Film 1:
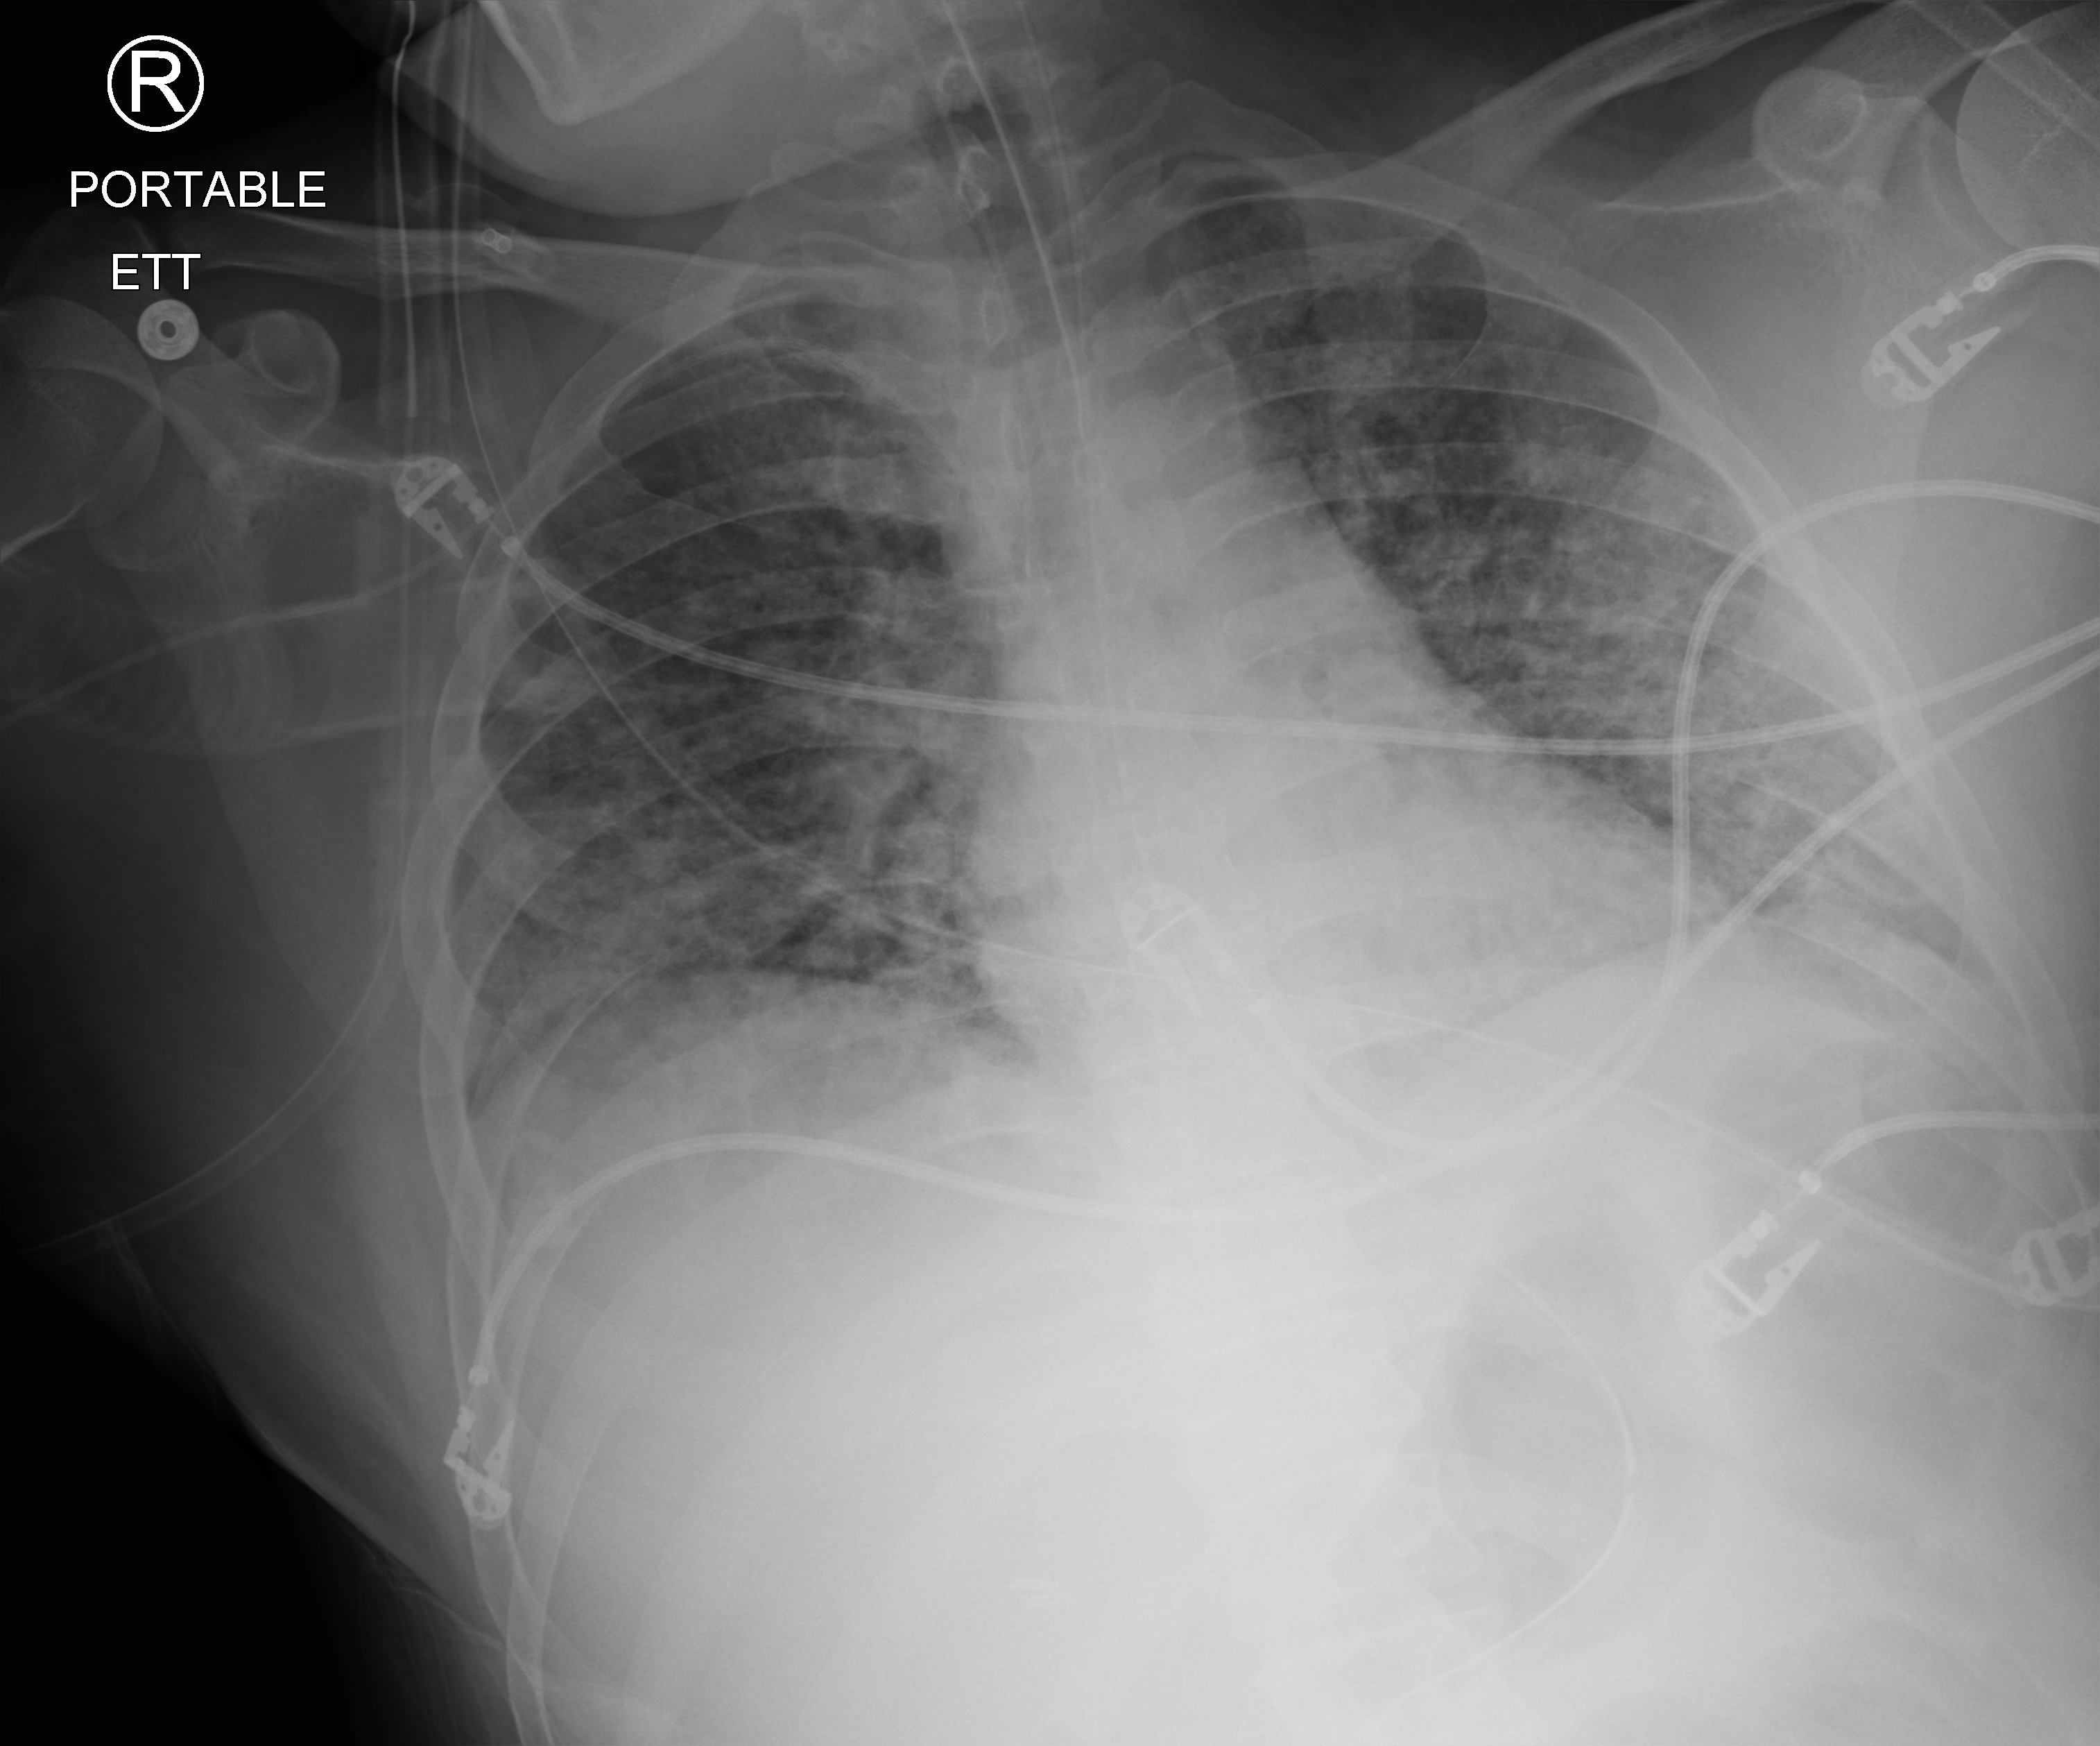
Frontal chest film.
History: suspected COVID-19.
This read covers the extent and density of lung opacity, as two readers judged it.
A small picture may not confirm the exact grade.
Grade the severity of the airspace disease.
Right lung: one reader saw mixed opacity, mostly ground-glass, involving over 75%; the other saw mixed opacity, mostly consolidation, involving over 75%. Left lung: one reader saw mixed opacity, mostly ground-glass, involving over 75%; the other saw mixed opacity, mostly consolidation, involving over 75%.
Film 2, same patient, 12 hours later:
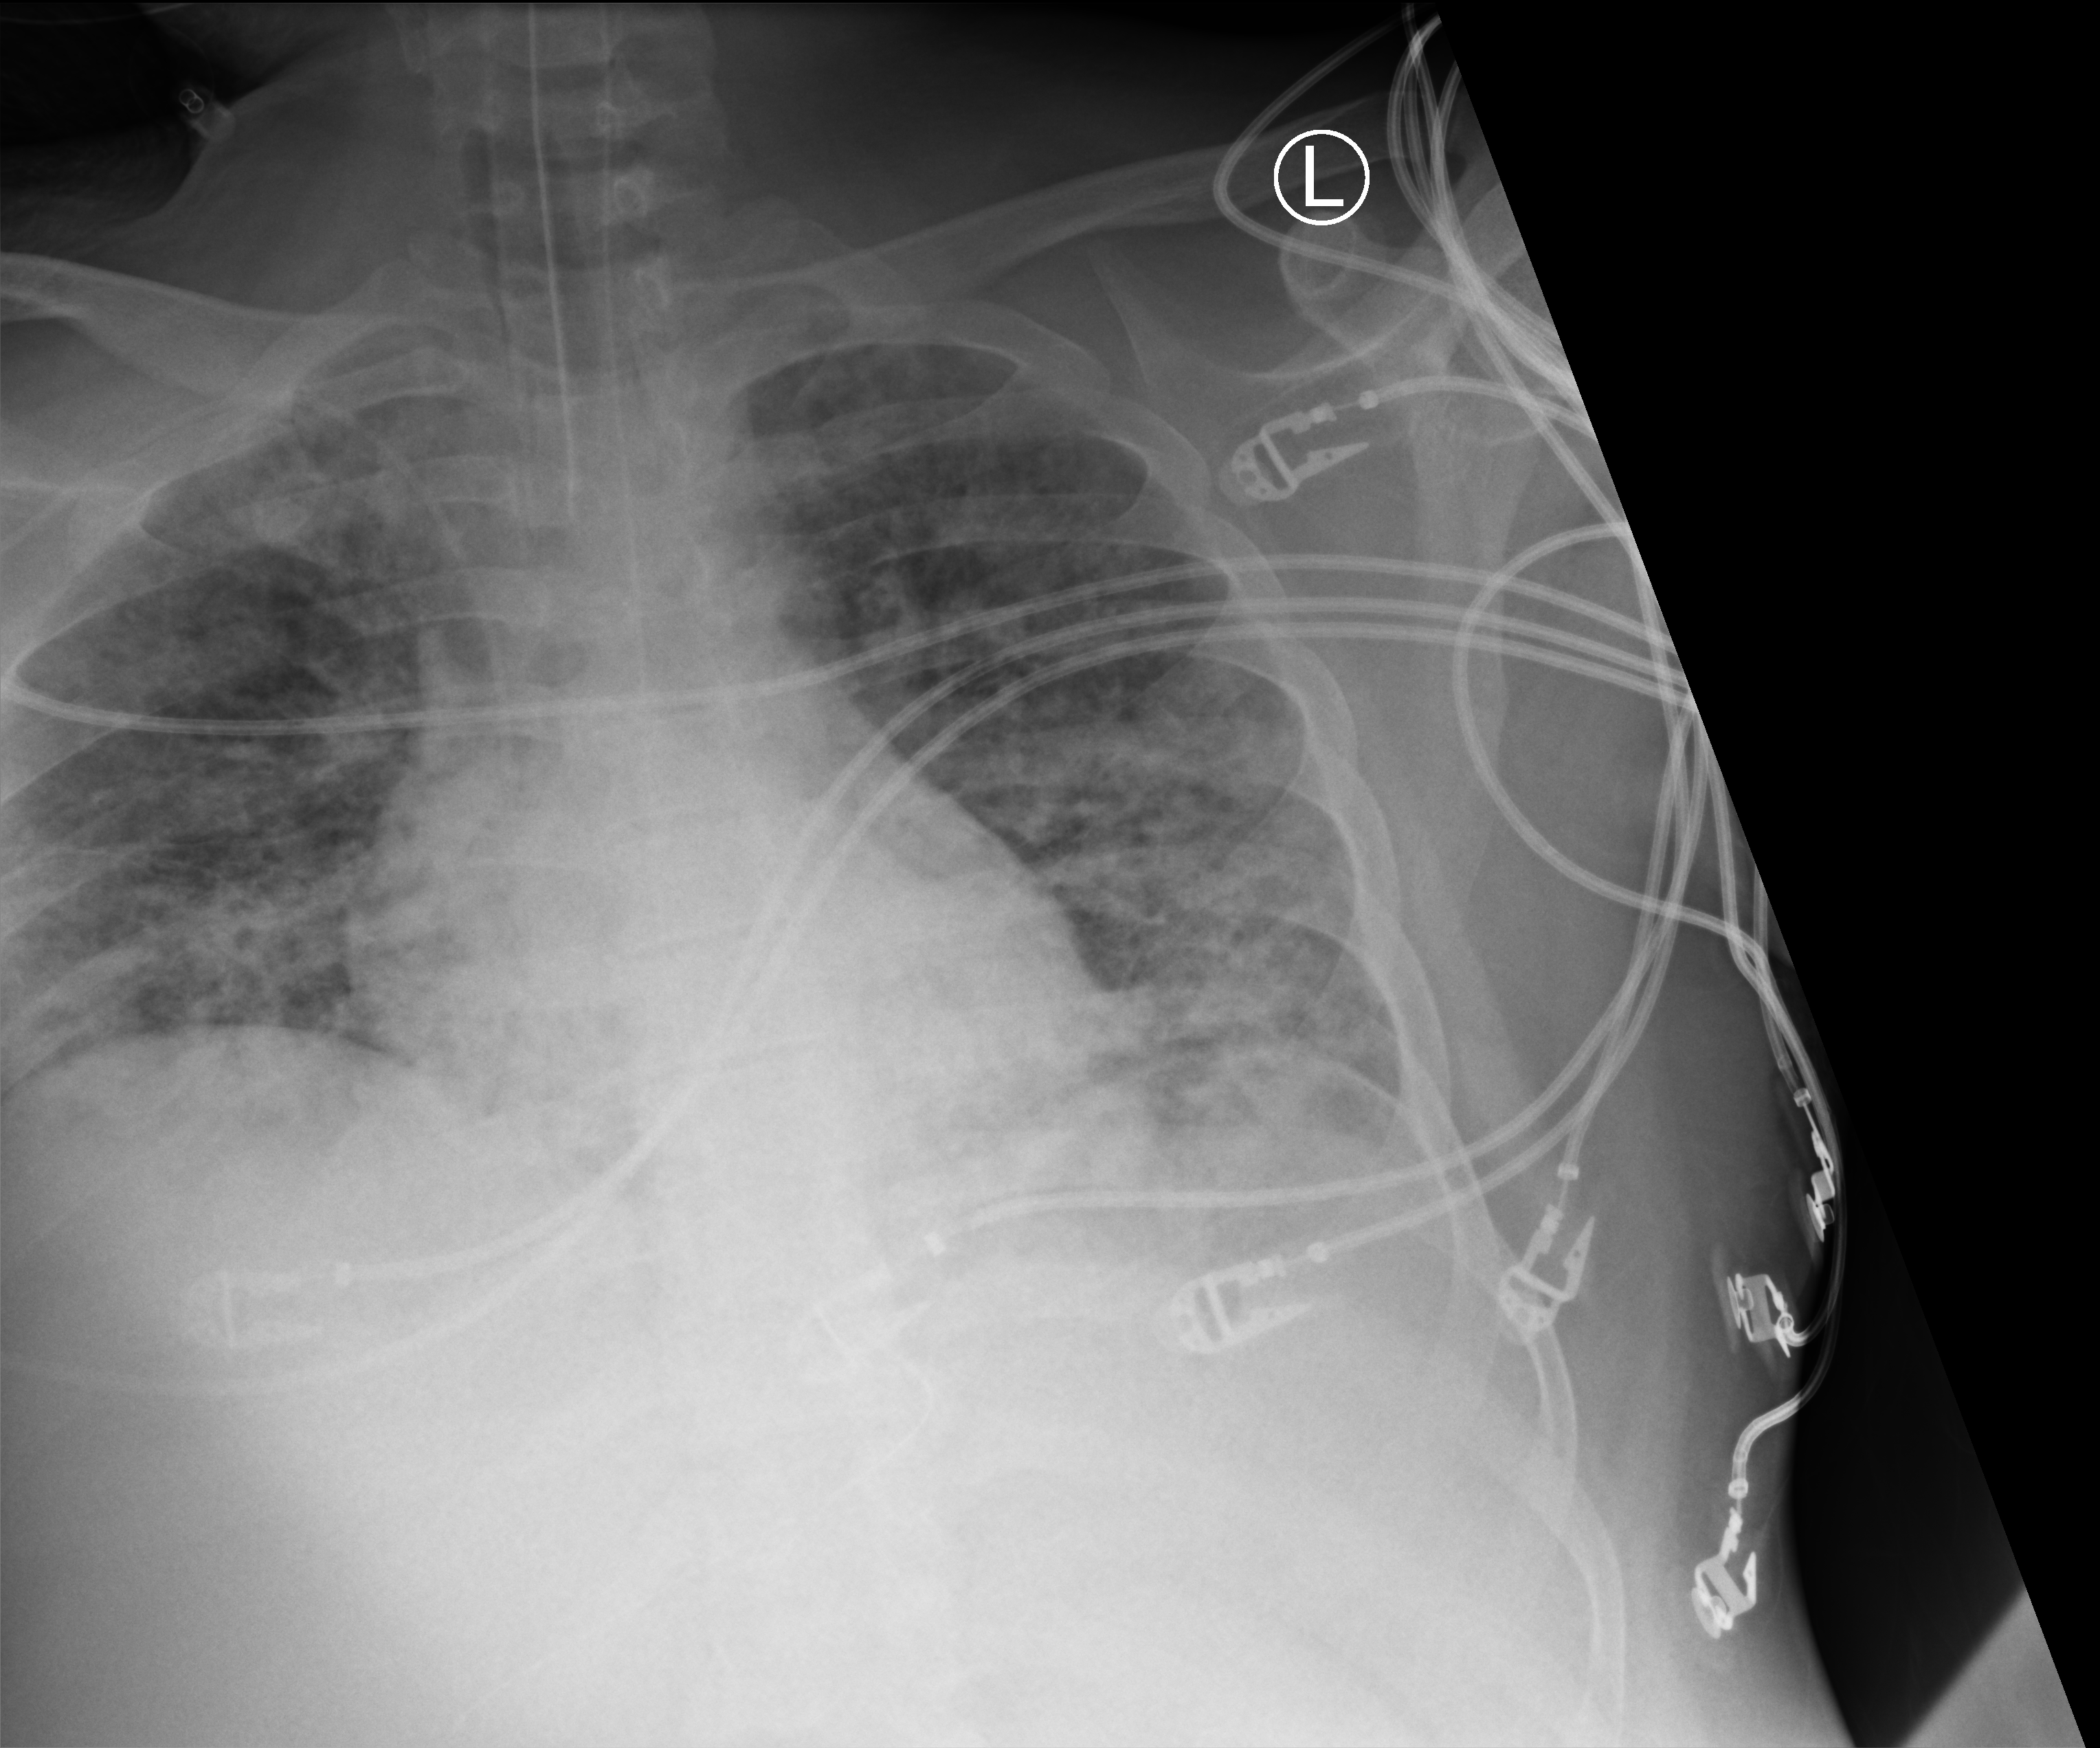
Right lung: one reader saw mixed opacity, mostly ground-glass, involving over 75%; the other saw mixed opacity, mostly consolidation, involving over 75%. Left lung: one reader saw mixed opacity, mostly ground-glass, involving over 75%; the other saw mixed opacity, mostly consolidation, involving over 75%.
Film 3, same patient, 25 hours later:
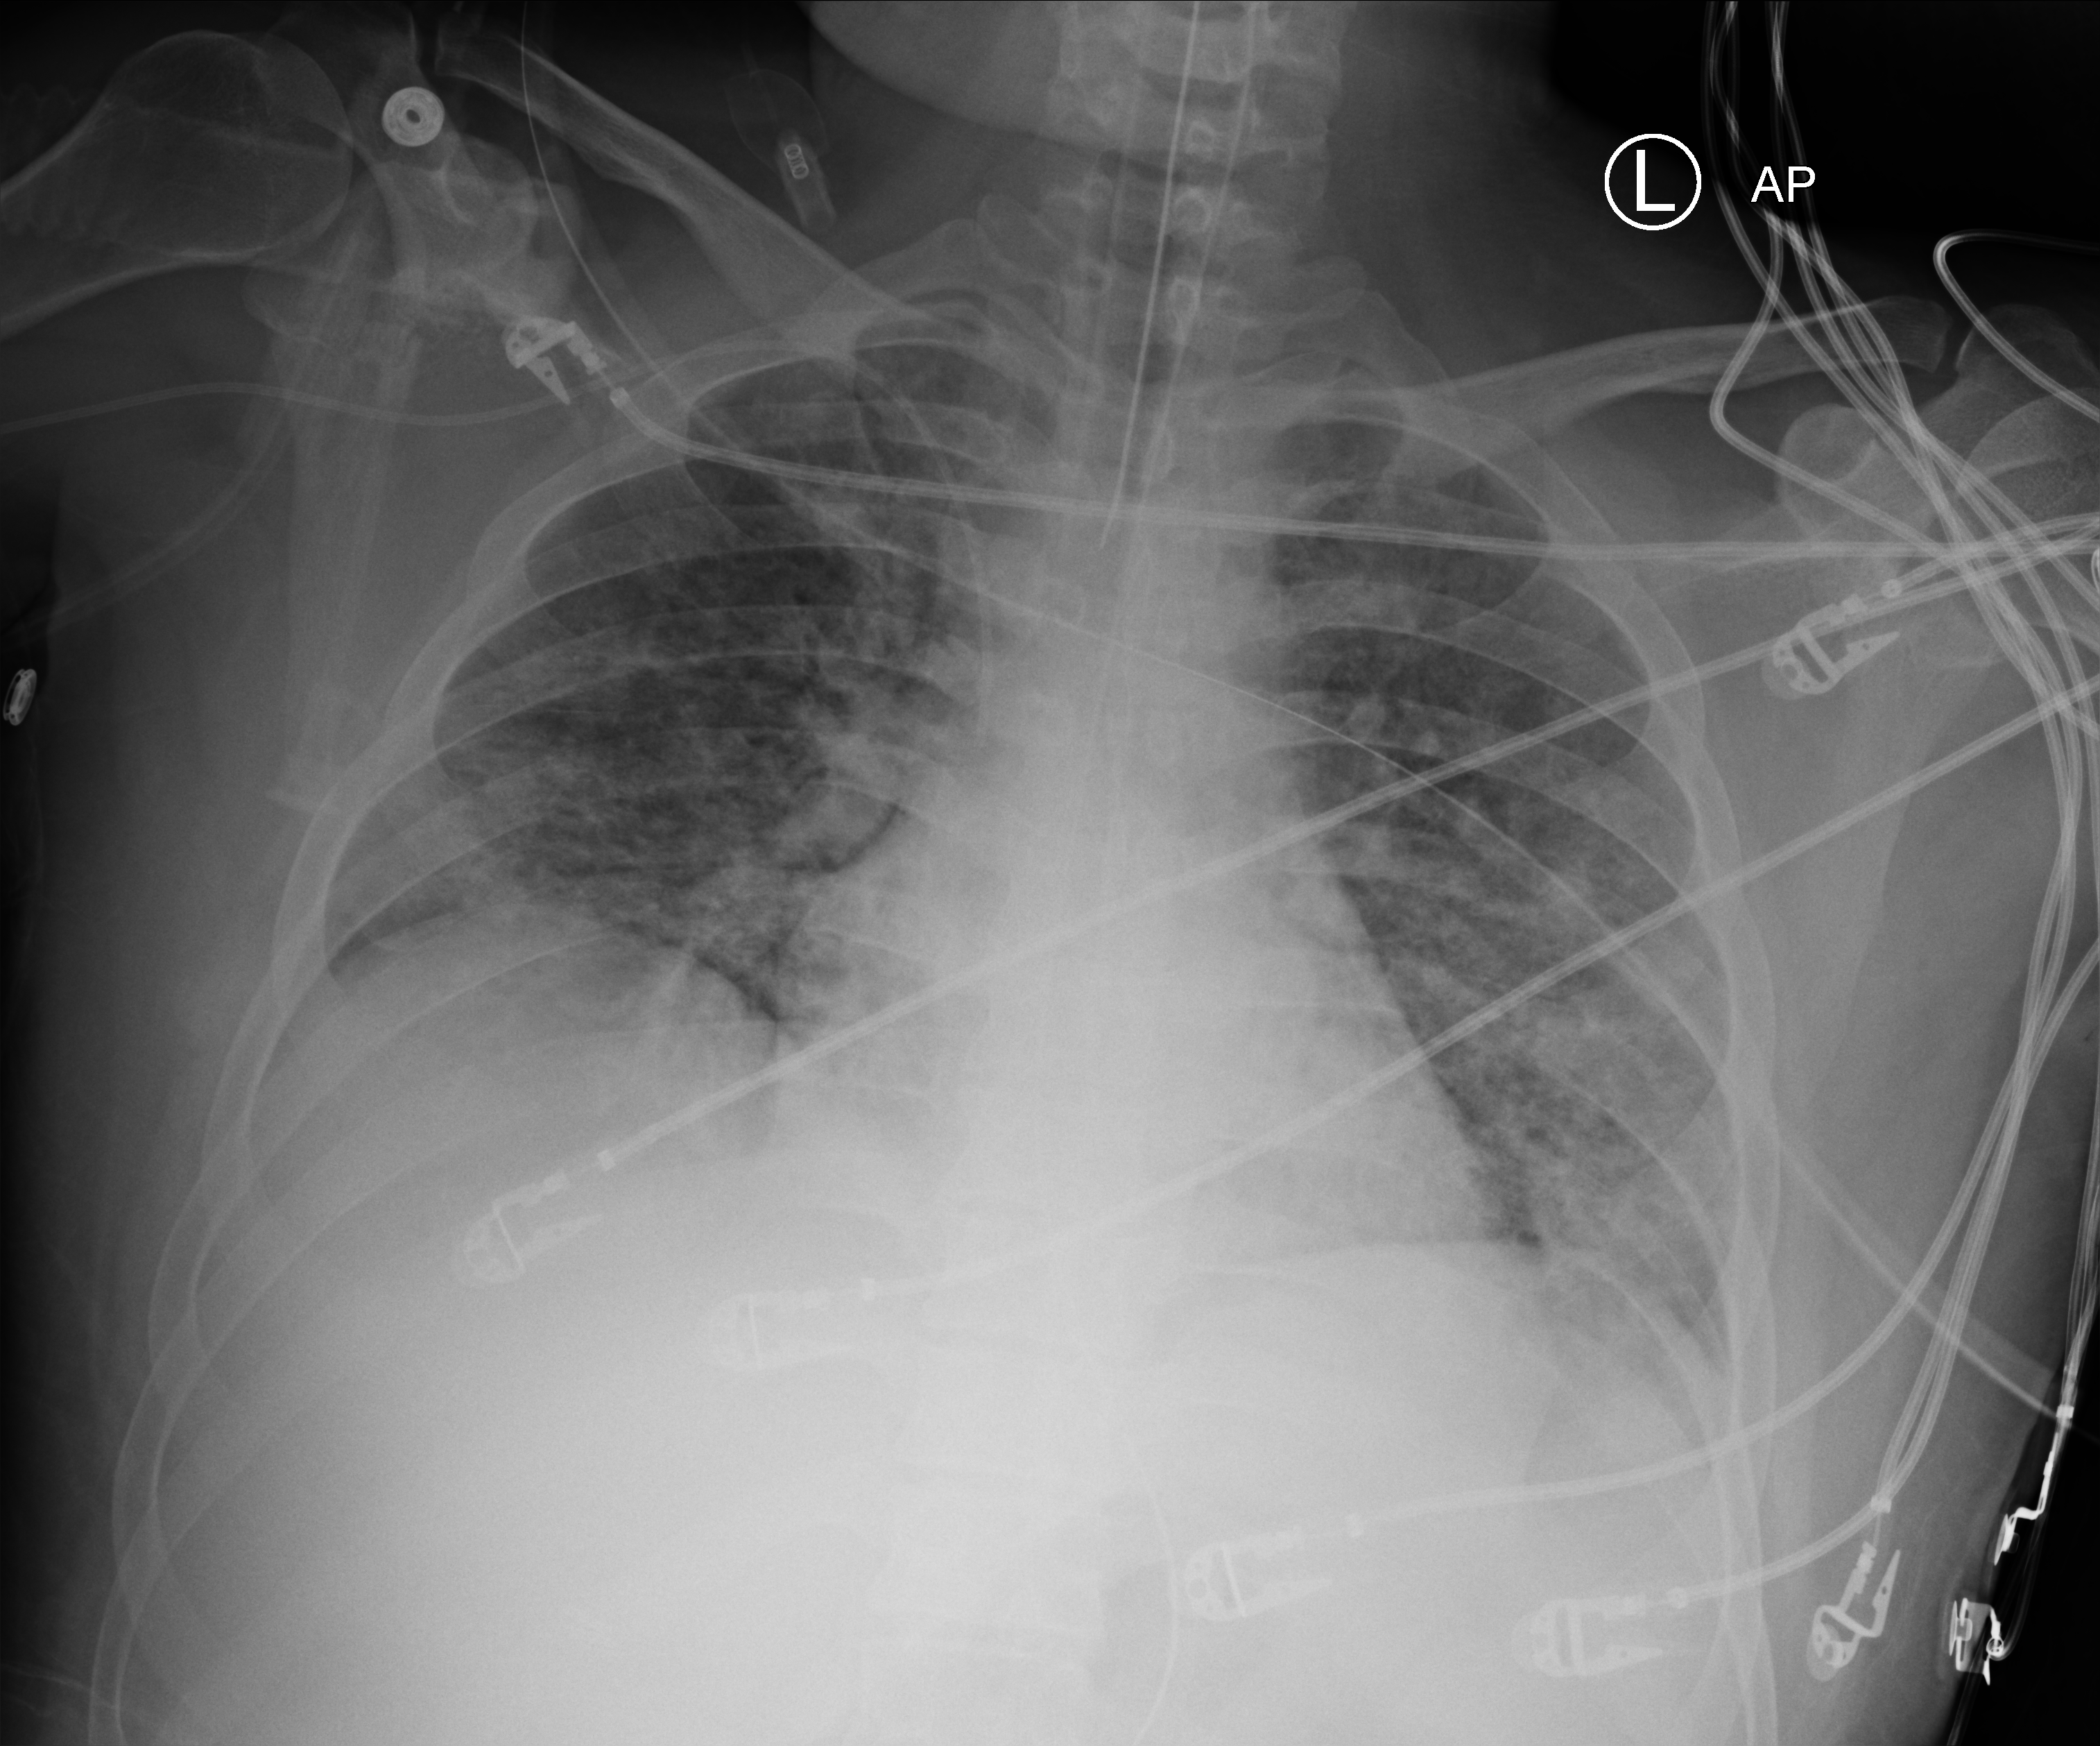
Right lung: mixed opacity, mostly ground-glass, involving 25–50%. Left lung: one reader saw mixed opacity, mostly ground-glass, involving 51–75%; the other saw mixed opacity, mostly consolidation, involving 51–75%.
Mean total extent fell from 8 of 8 on the first film to 5 on the last.